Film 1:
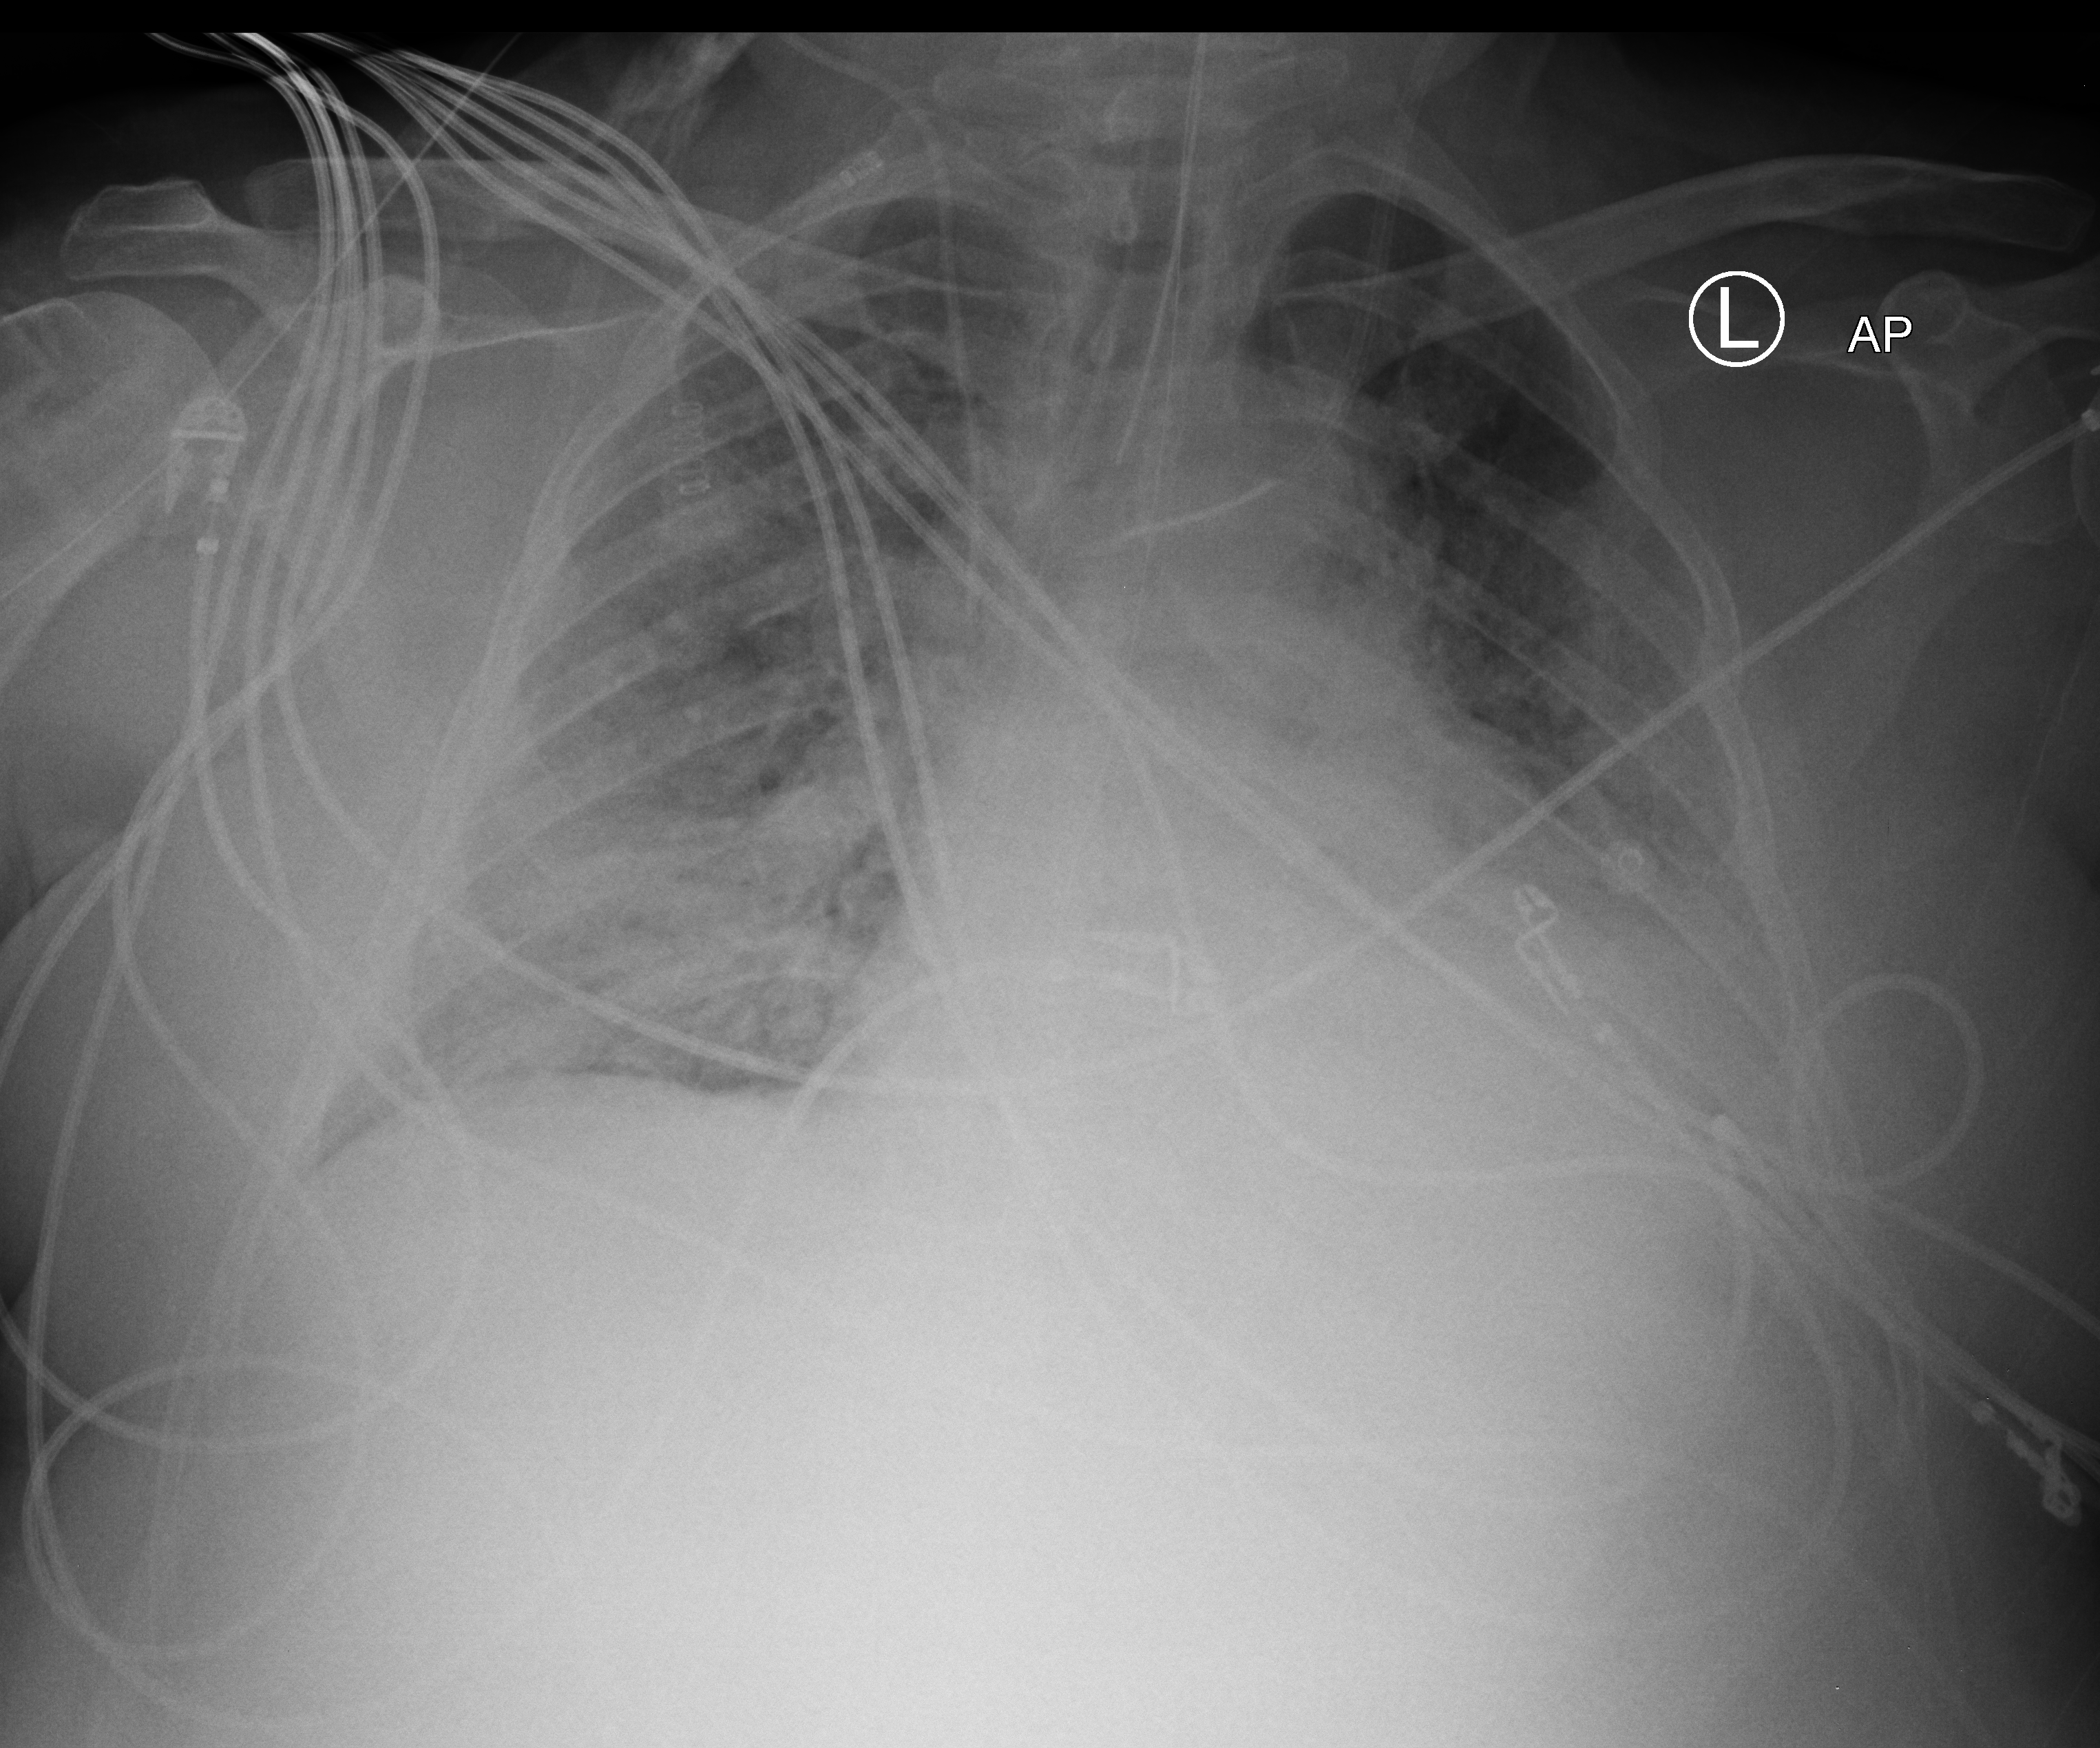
Frontal chest film.
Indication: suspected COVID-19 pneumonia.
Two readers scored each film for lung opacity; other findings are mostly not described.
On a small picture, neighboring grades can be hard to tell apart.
Right lung: mixed opacity, mostly ground-glass, involving 51–75%. Left lung: one reader saw ground-glass opacity, involving 25–50%; the other saw mixed opacity, mostly ground-glass, involving 51–75%.
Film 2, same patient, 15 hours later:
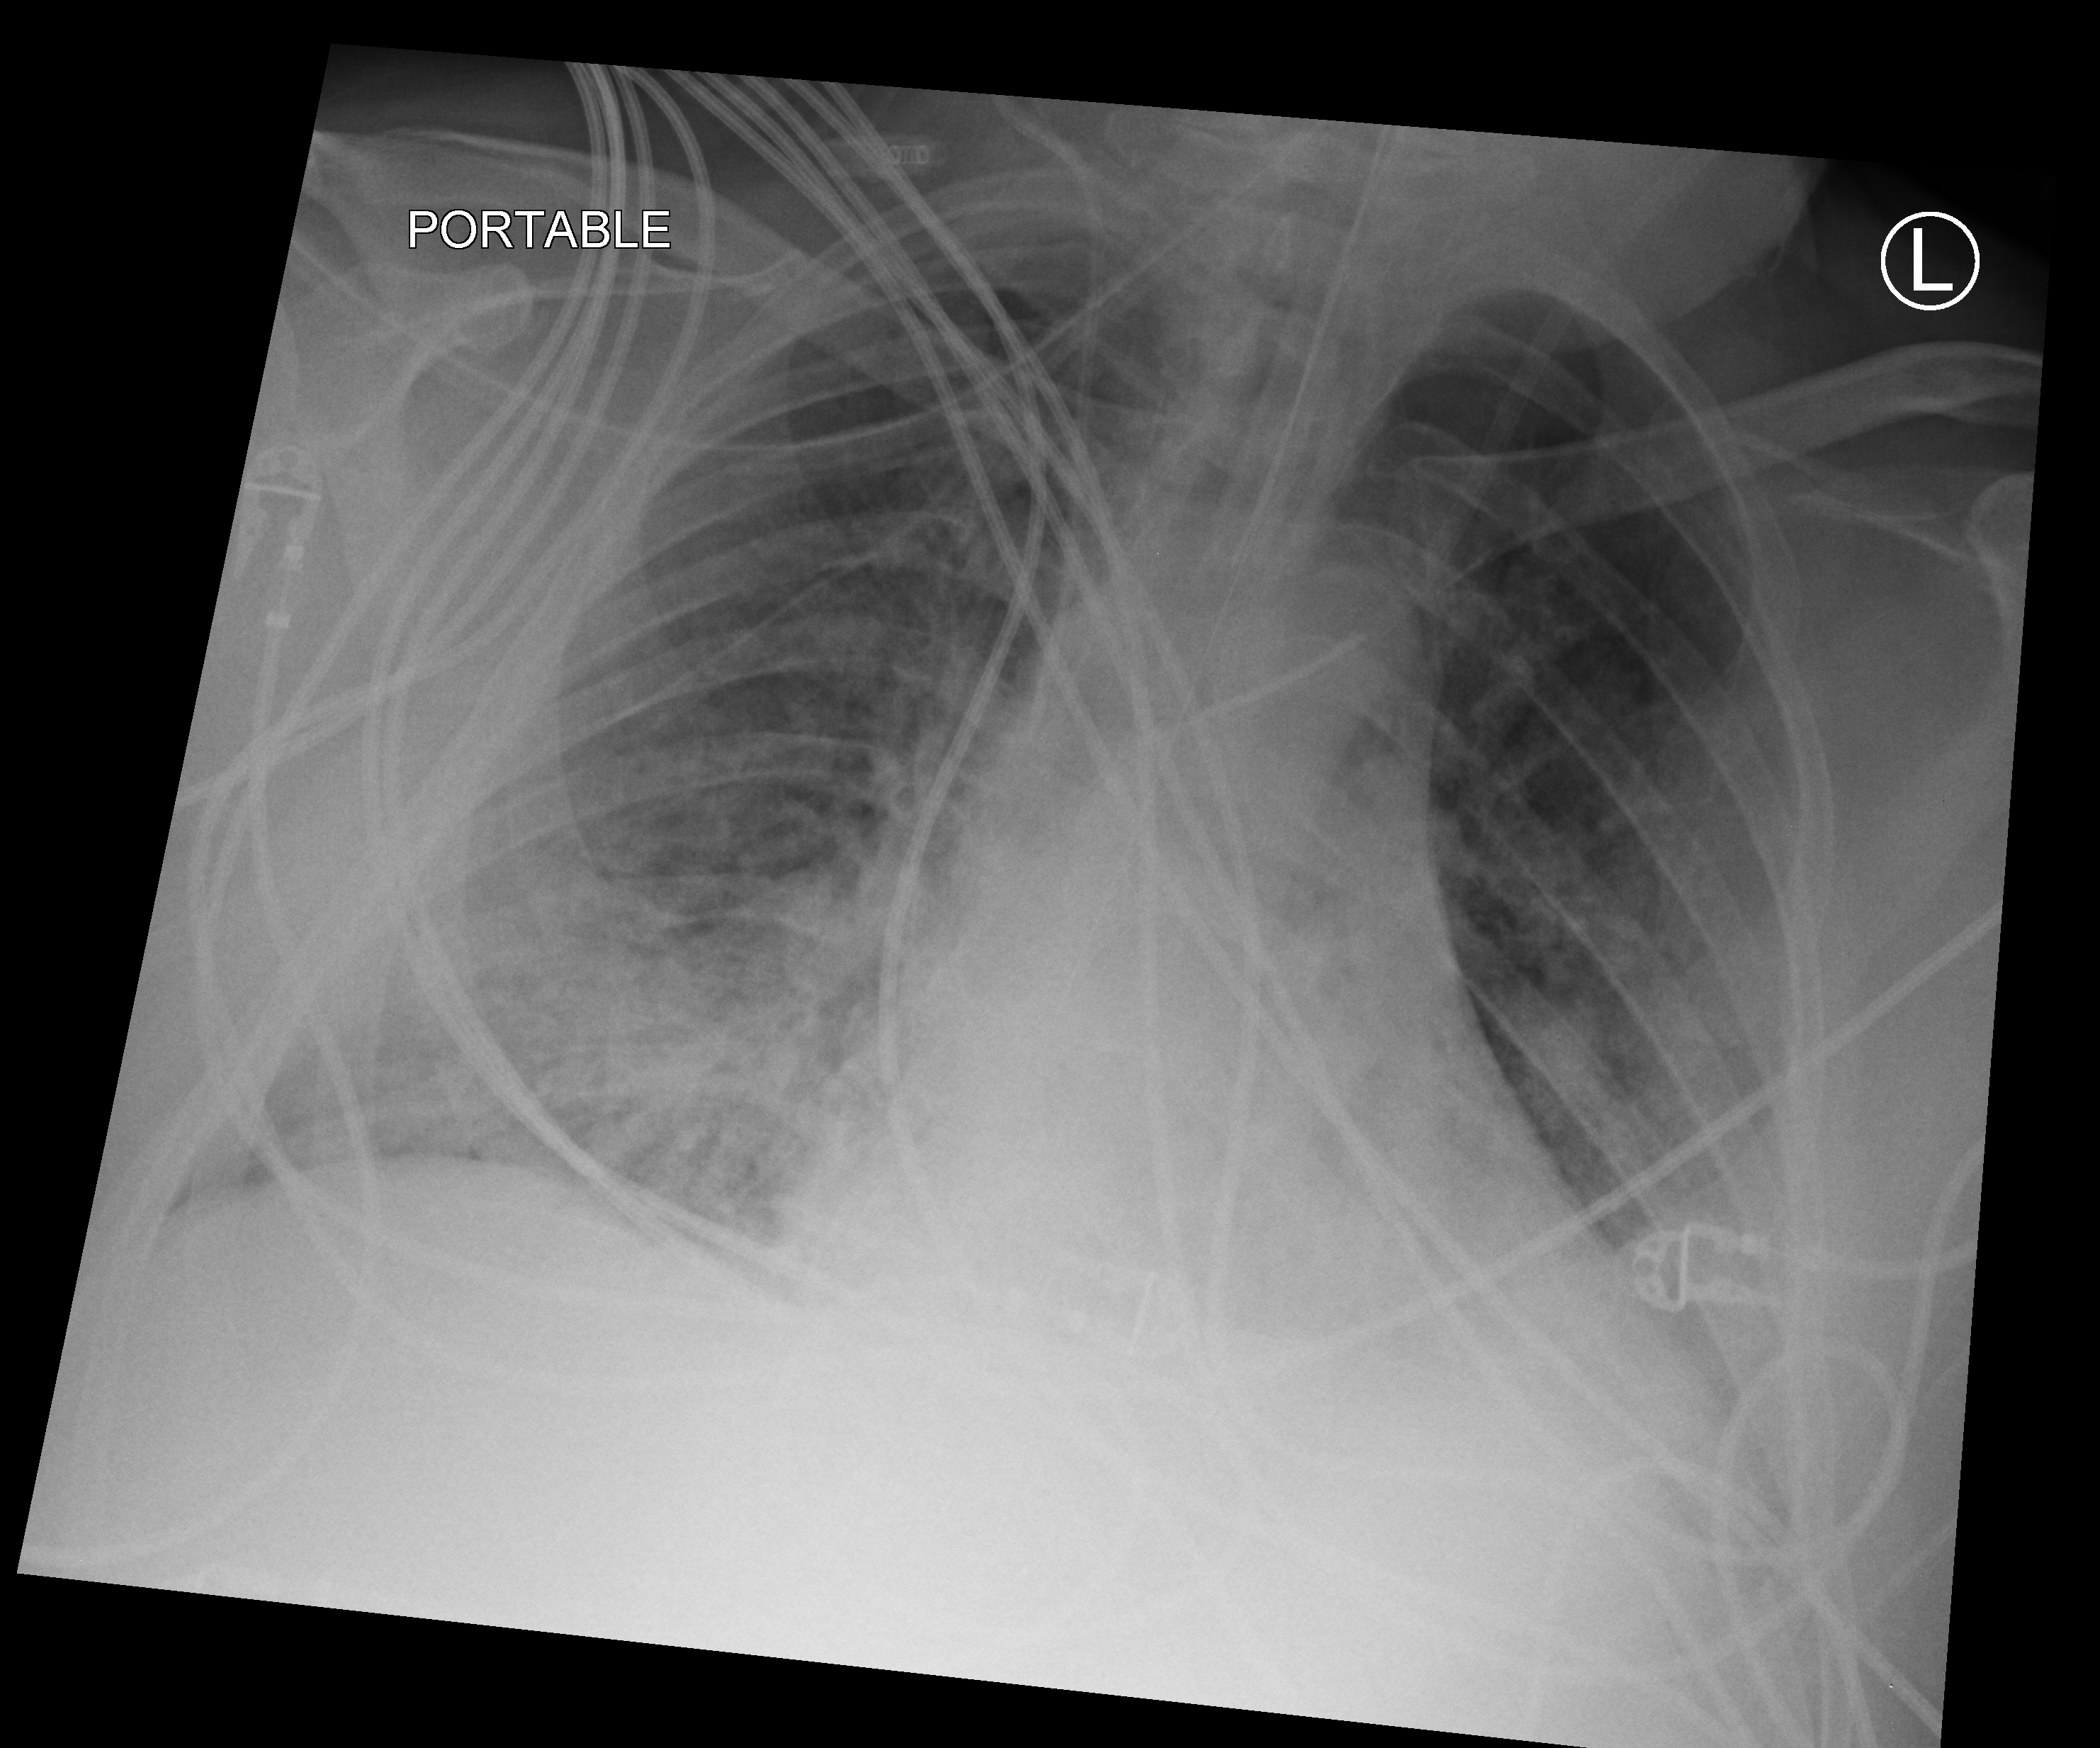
Right lung: one reader saw ground-glass opacity, involving 25–50%; the other saw mixed opacity, mostly ground-glass, involving 25–50%. Left lung: one reader saw ground-glass opacity, involving 51–75%; the other saw mixed opacity, mostly ground-glass, involving 25–50%.
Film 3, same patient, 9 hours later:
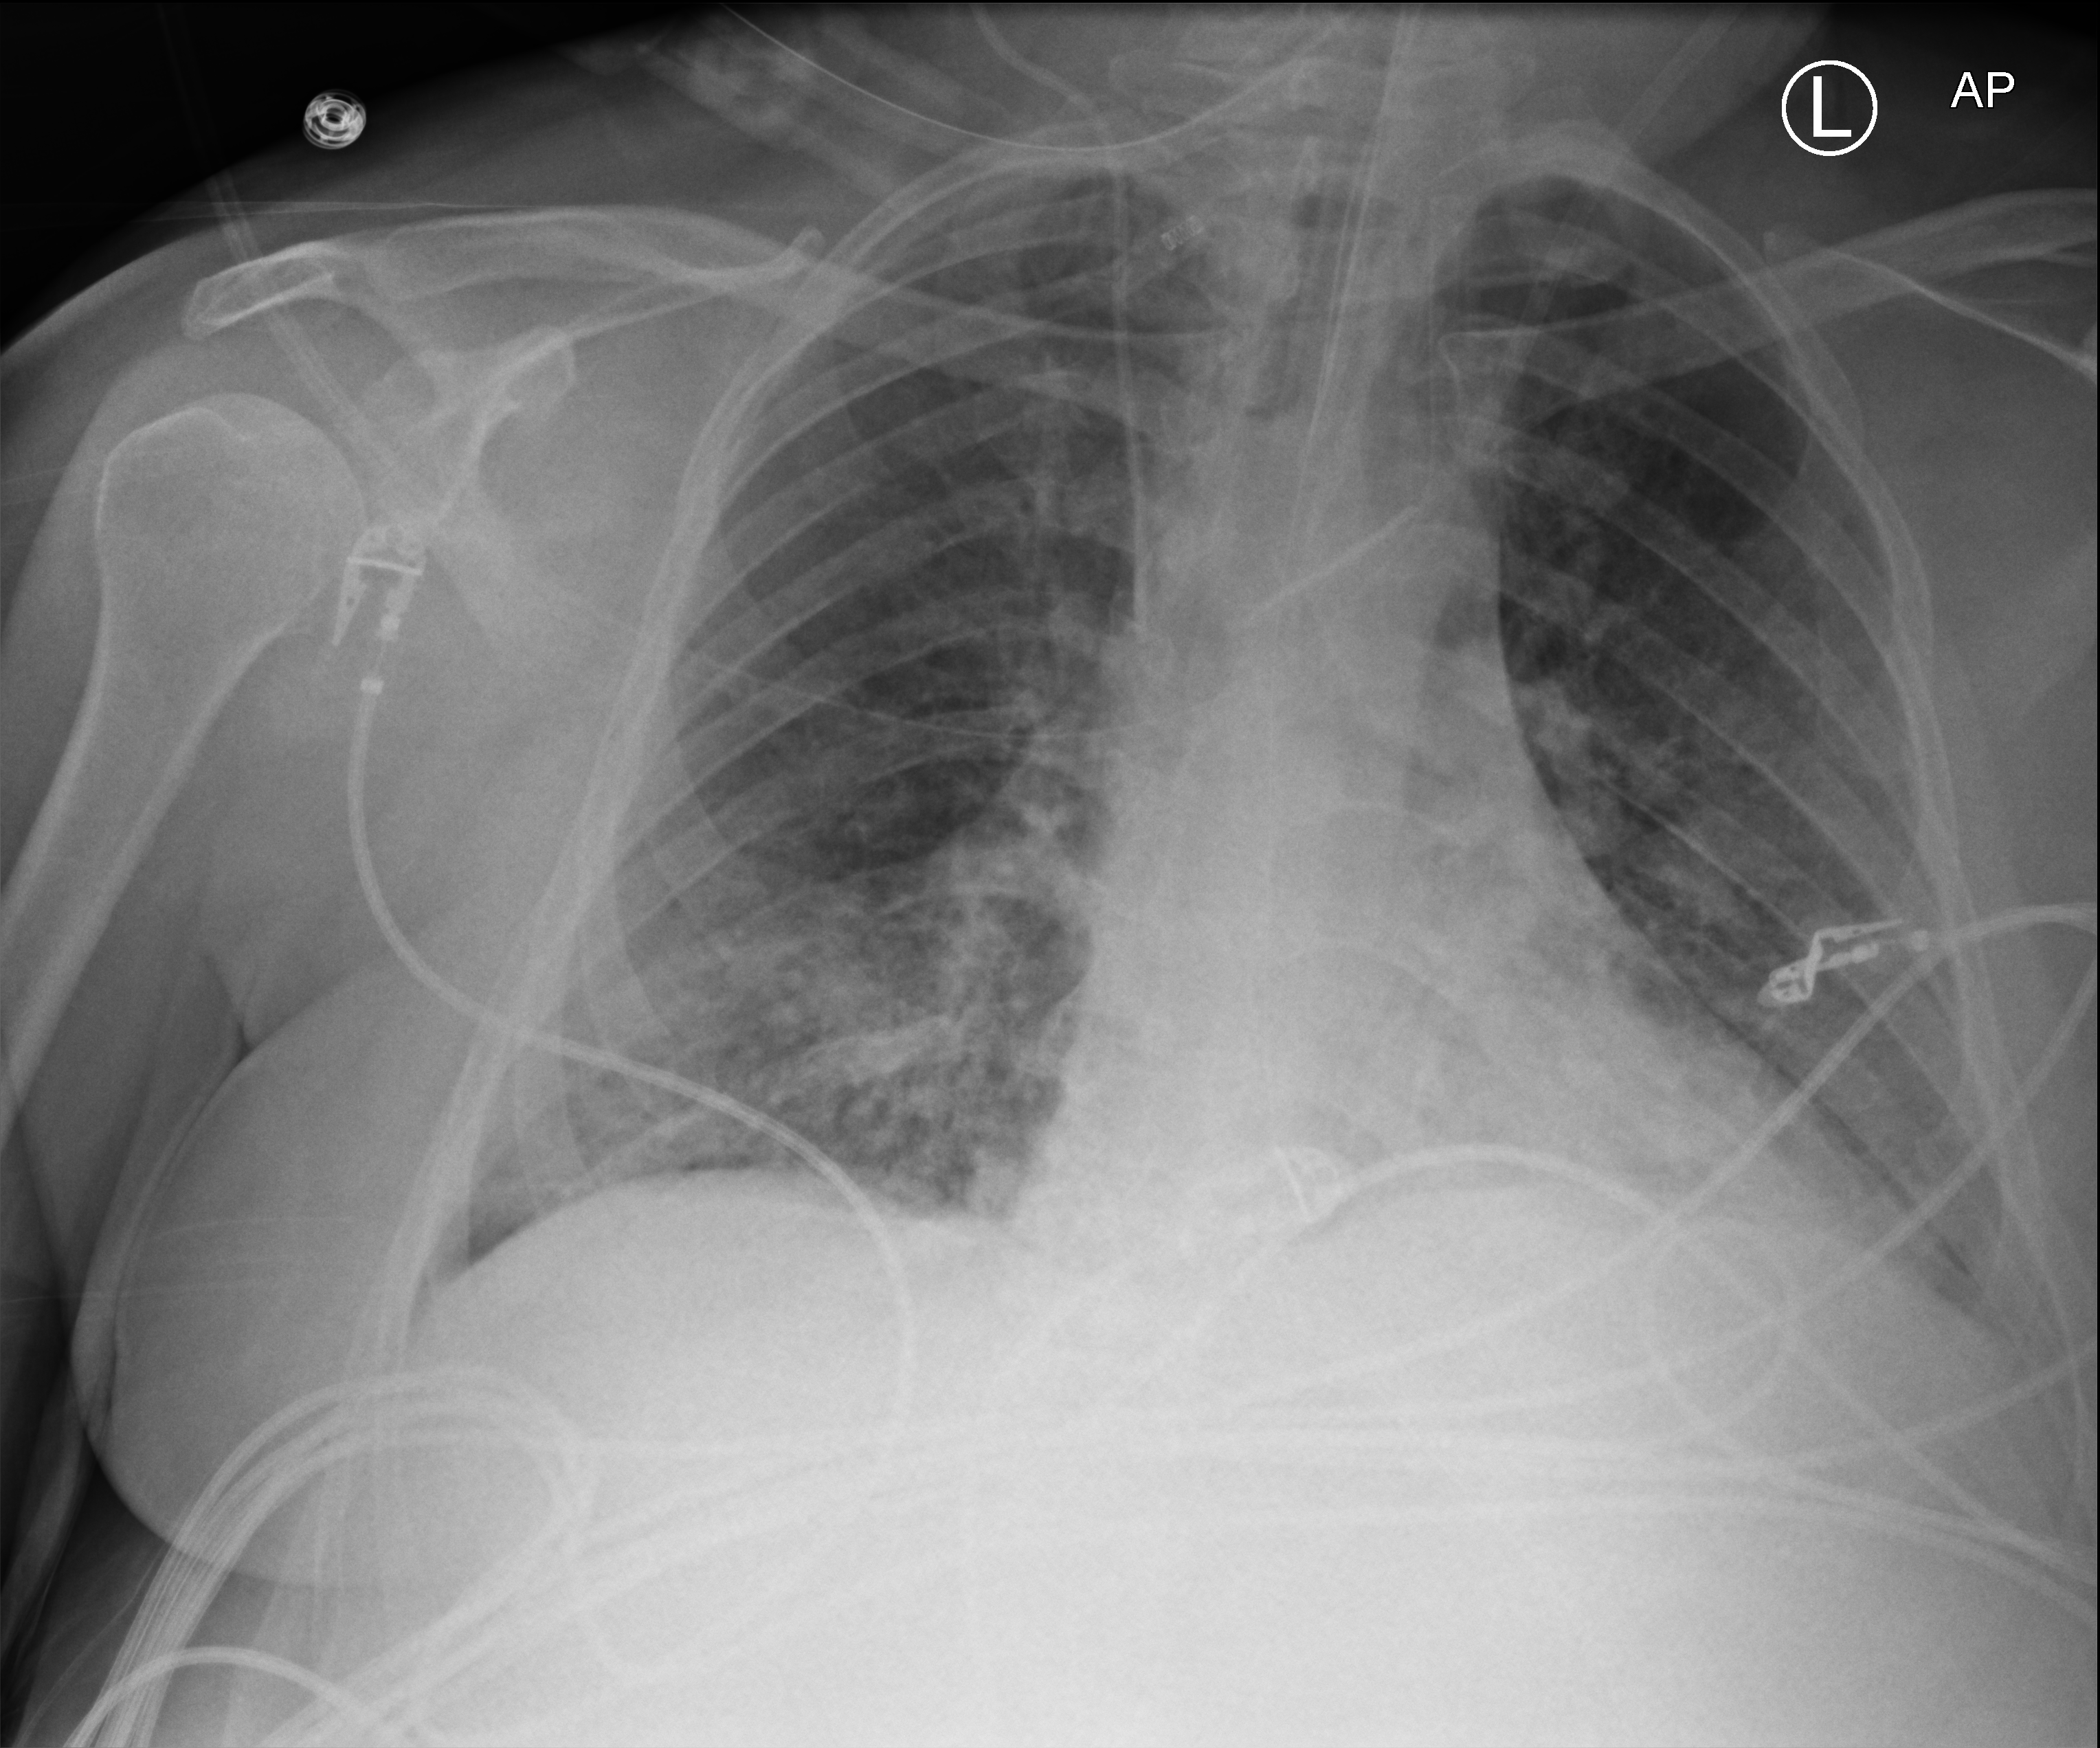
Right lung: mixed opacity, mostly ground-glass, involving 25–50%. Left lung: mixed opacity, mostly ground-glass, involving 25–75% (readers differ).
Note: left lung not entirely included.
Mean total extent fell from 5.5 of 8 on the first film to 4.5 on the last.